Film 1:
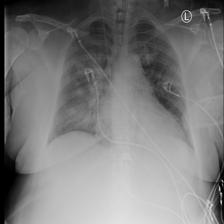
Frontal chest radiograph.
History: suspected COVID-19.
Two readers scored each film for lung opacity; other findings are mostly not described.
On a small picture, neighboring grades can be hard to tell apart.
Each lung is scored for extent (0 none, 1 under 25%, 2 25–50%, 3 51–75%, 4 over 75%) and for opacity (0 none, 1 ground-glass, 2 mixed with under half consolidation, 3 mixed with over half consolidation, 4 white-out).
{"reads": [{"right_extent": 3, "right_opacity": 2, "left_extent": 1, "left_opacity": 1}, {"right_extent": 3, "right_opacity": 2, "left_extent": 2, "left_opacity": 1}]}
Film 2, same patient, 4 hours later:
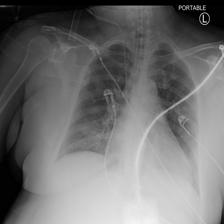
{"reads": [{"right_extent": 3, "right_opacity": 1, "left_extent": 1, "left_opacity": 1}, {"right_extent": 2, "right_opacity": 1, "left_extent": 2, "left_opacity": 1}]}
Mean total extent fell from 4.5 of 8 on the first film to 4 on the last.